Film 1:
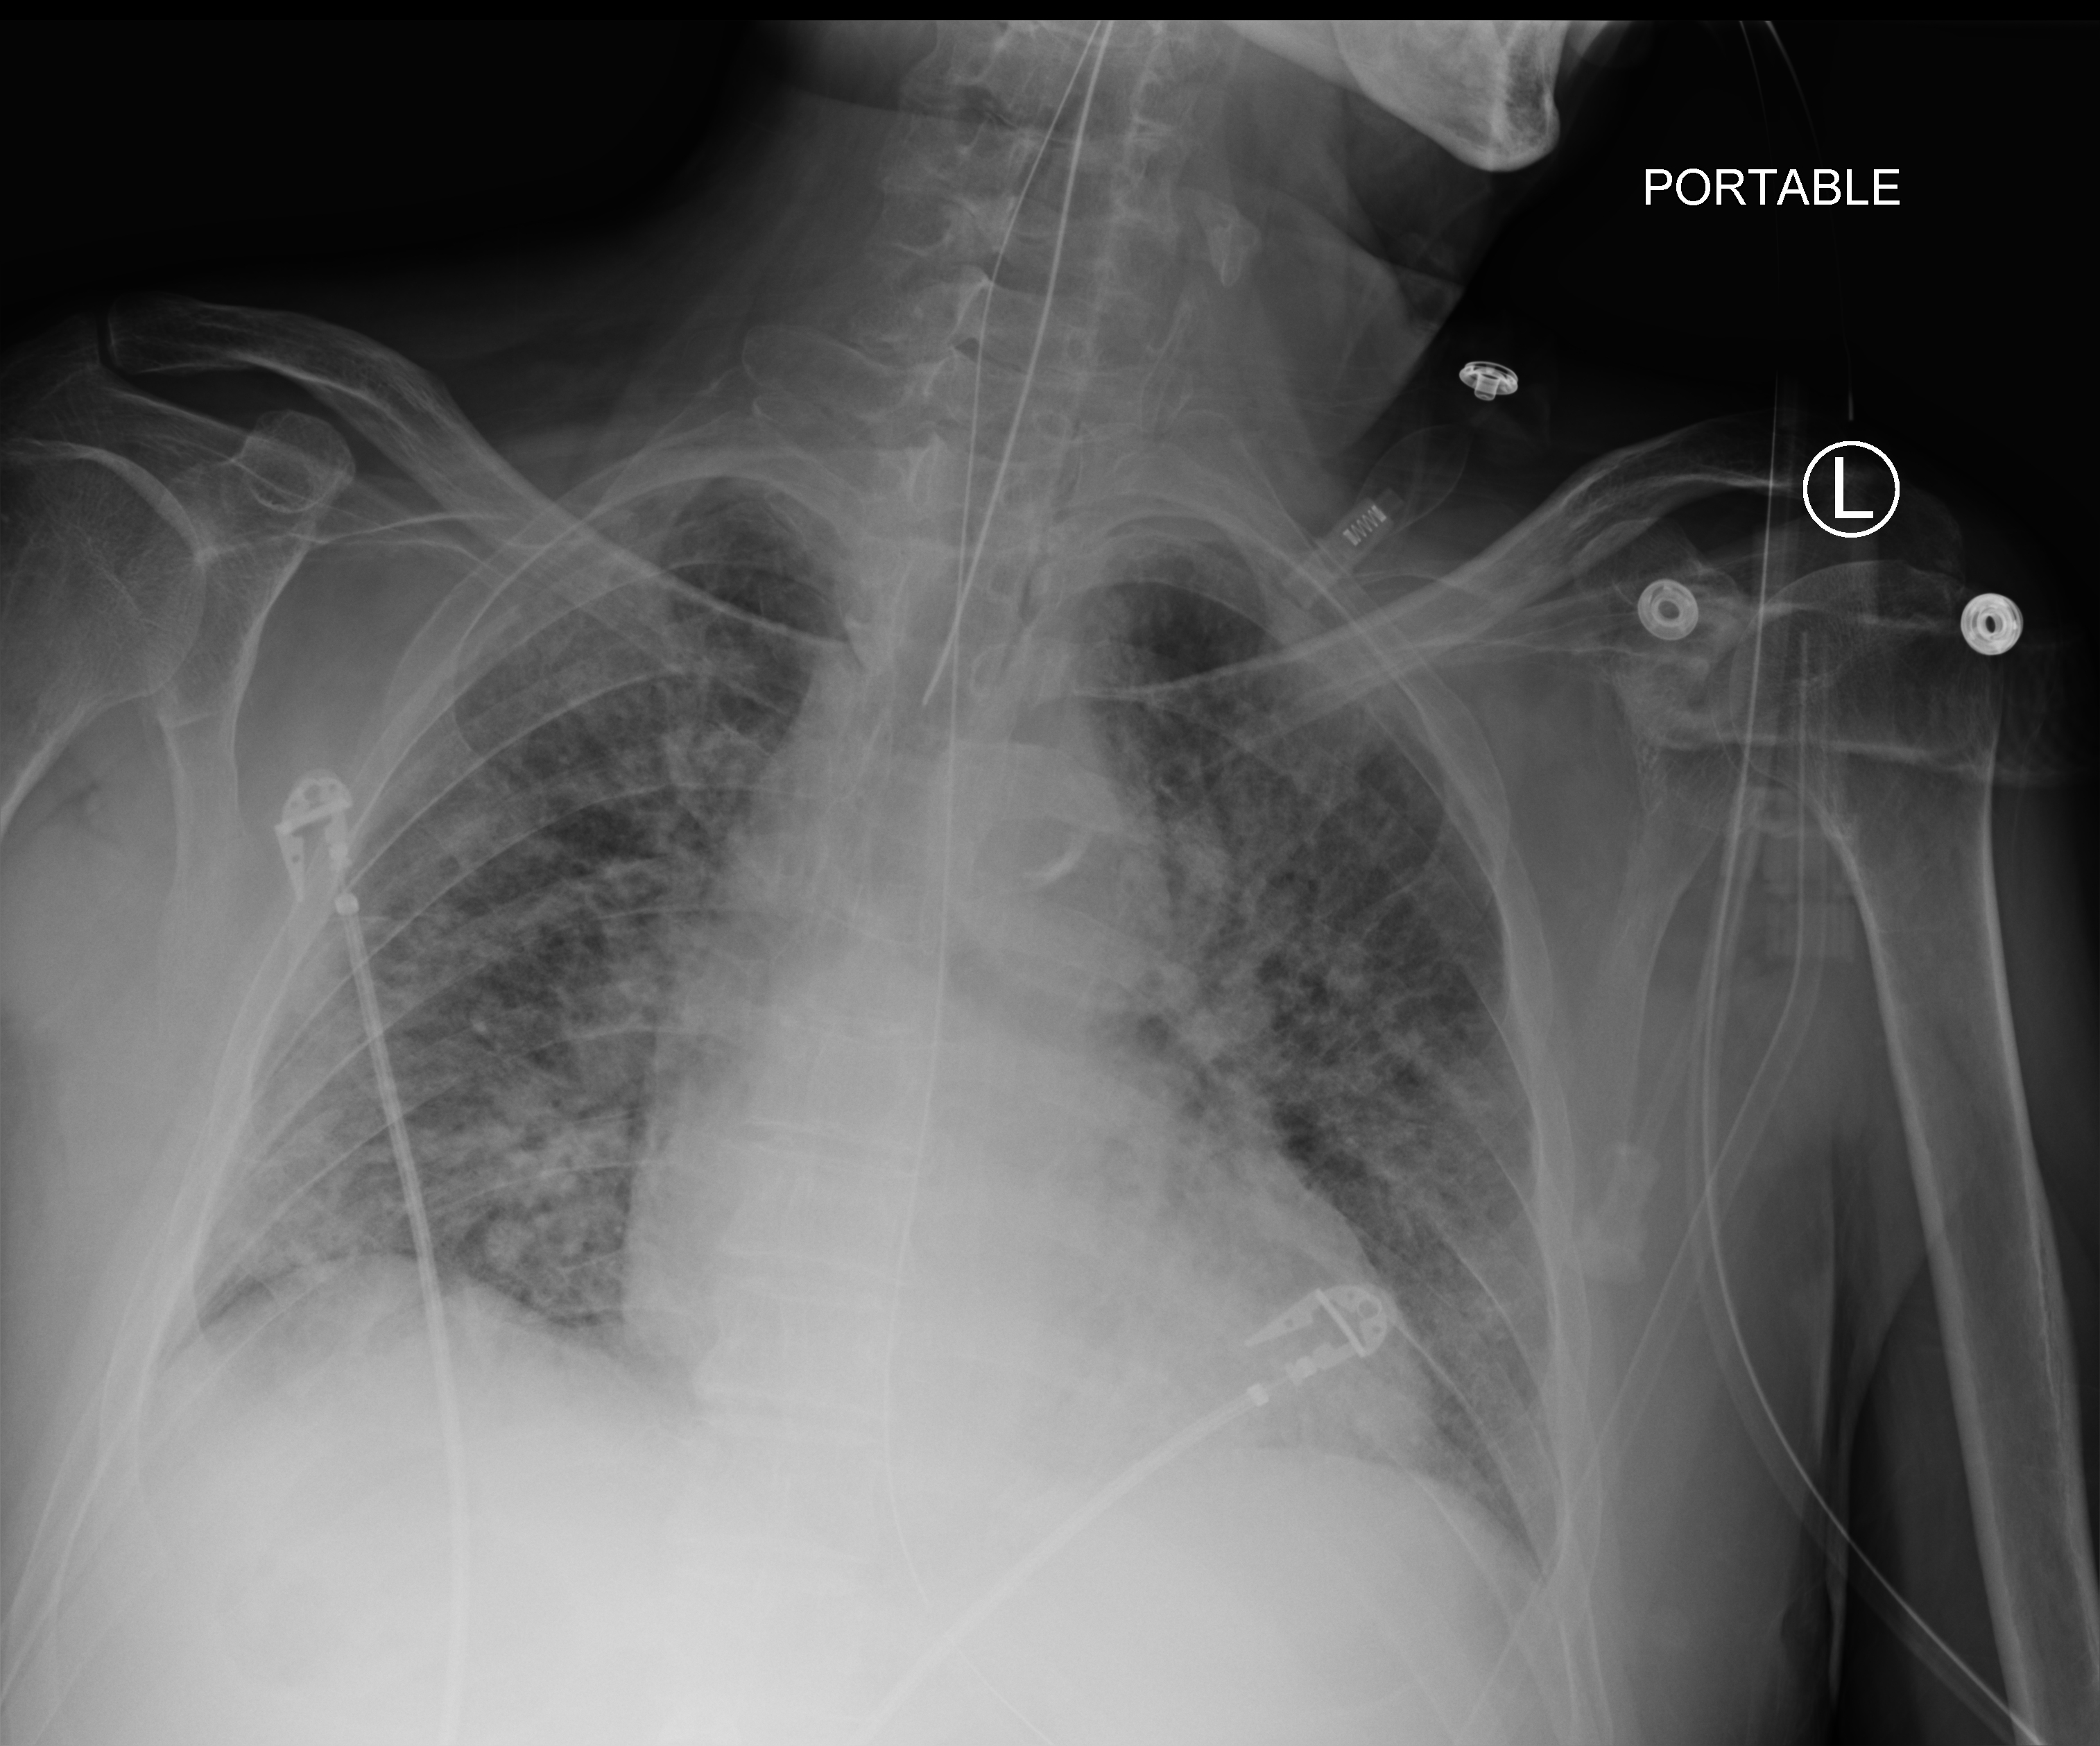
Frontal chest radiograph.
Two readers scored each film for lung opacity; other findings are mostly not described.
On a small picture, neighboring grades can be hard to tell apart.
Right lung: mixed opacity, mostly ground-glass, involving over 75%. Left lung: one reader saw mixed opacity, mostly ground-glass, involving over 75%; the other saw mixed opacity, mostly consolidation, involving over 75%.
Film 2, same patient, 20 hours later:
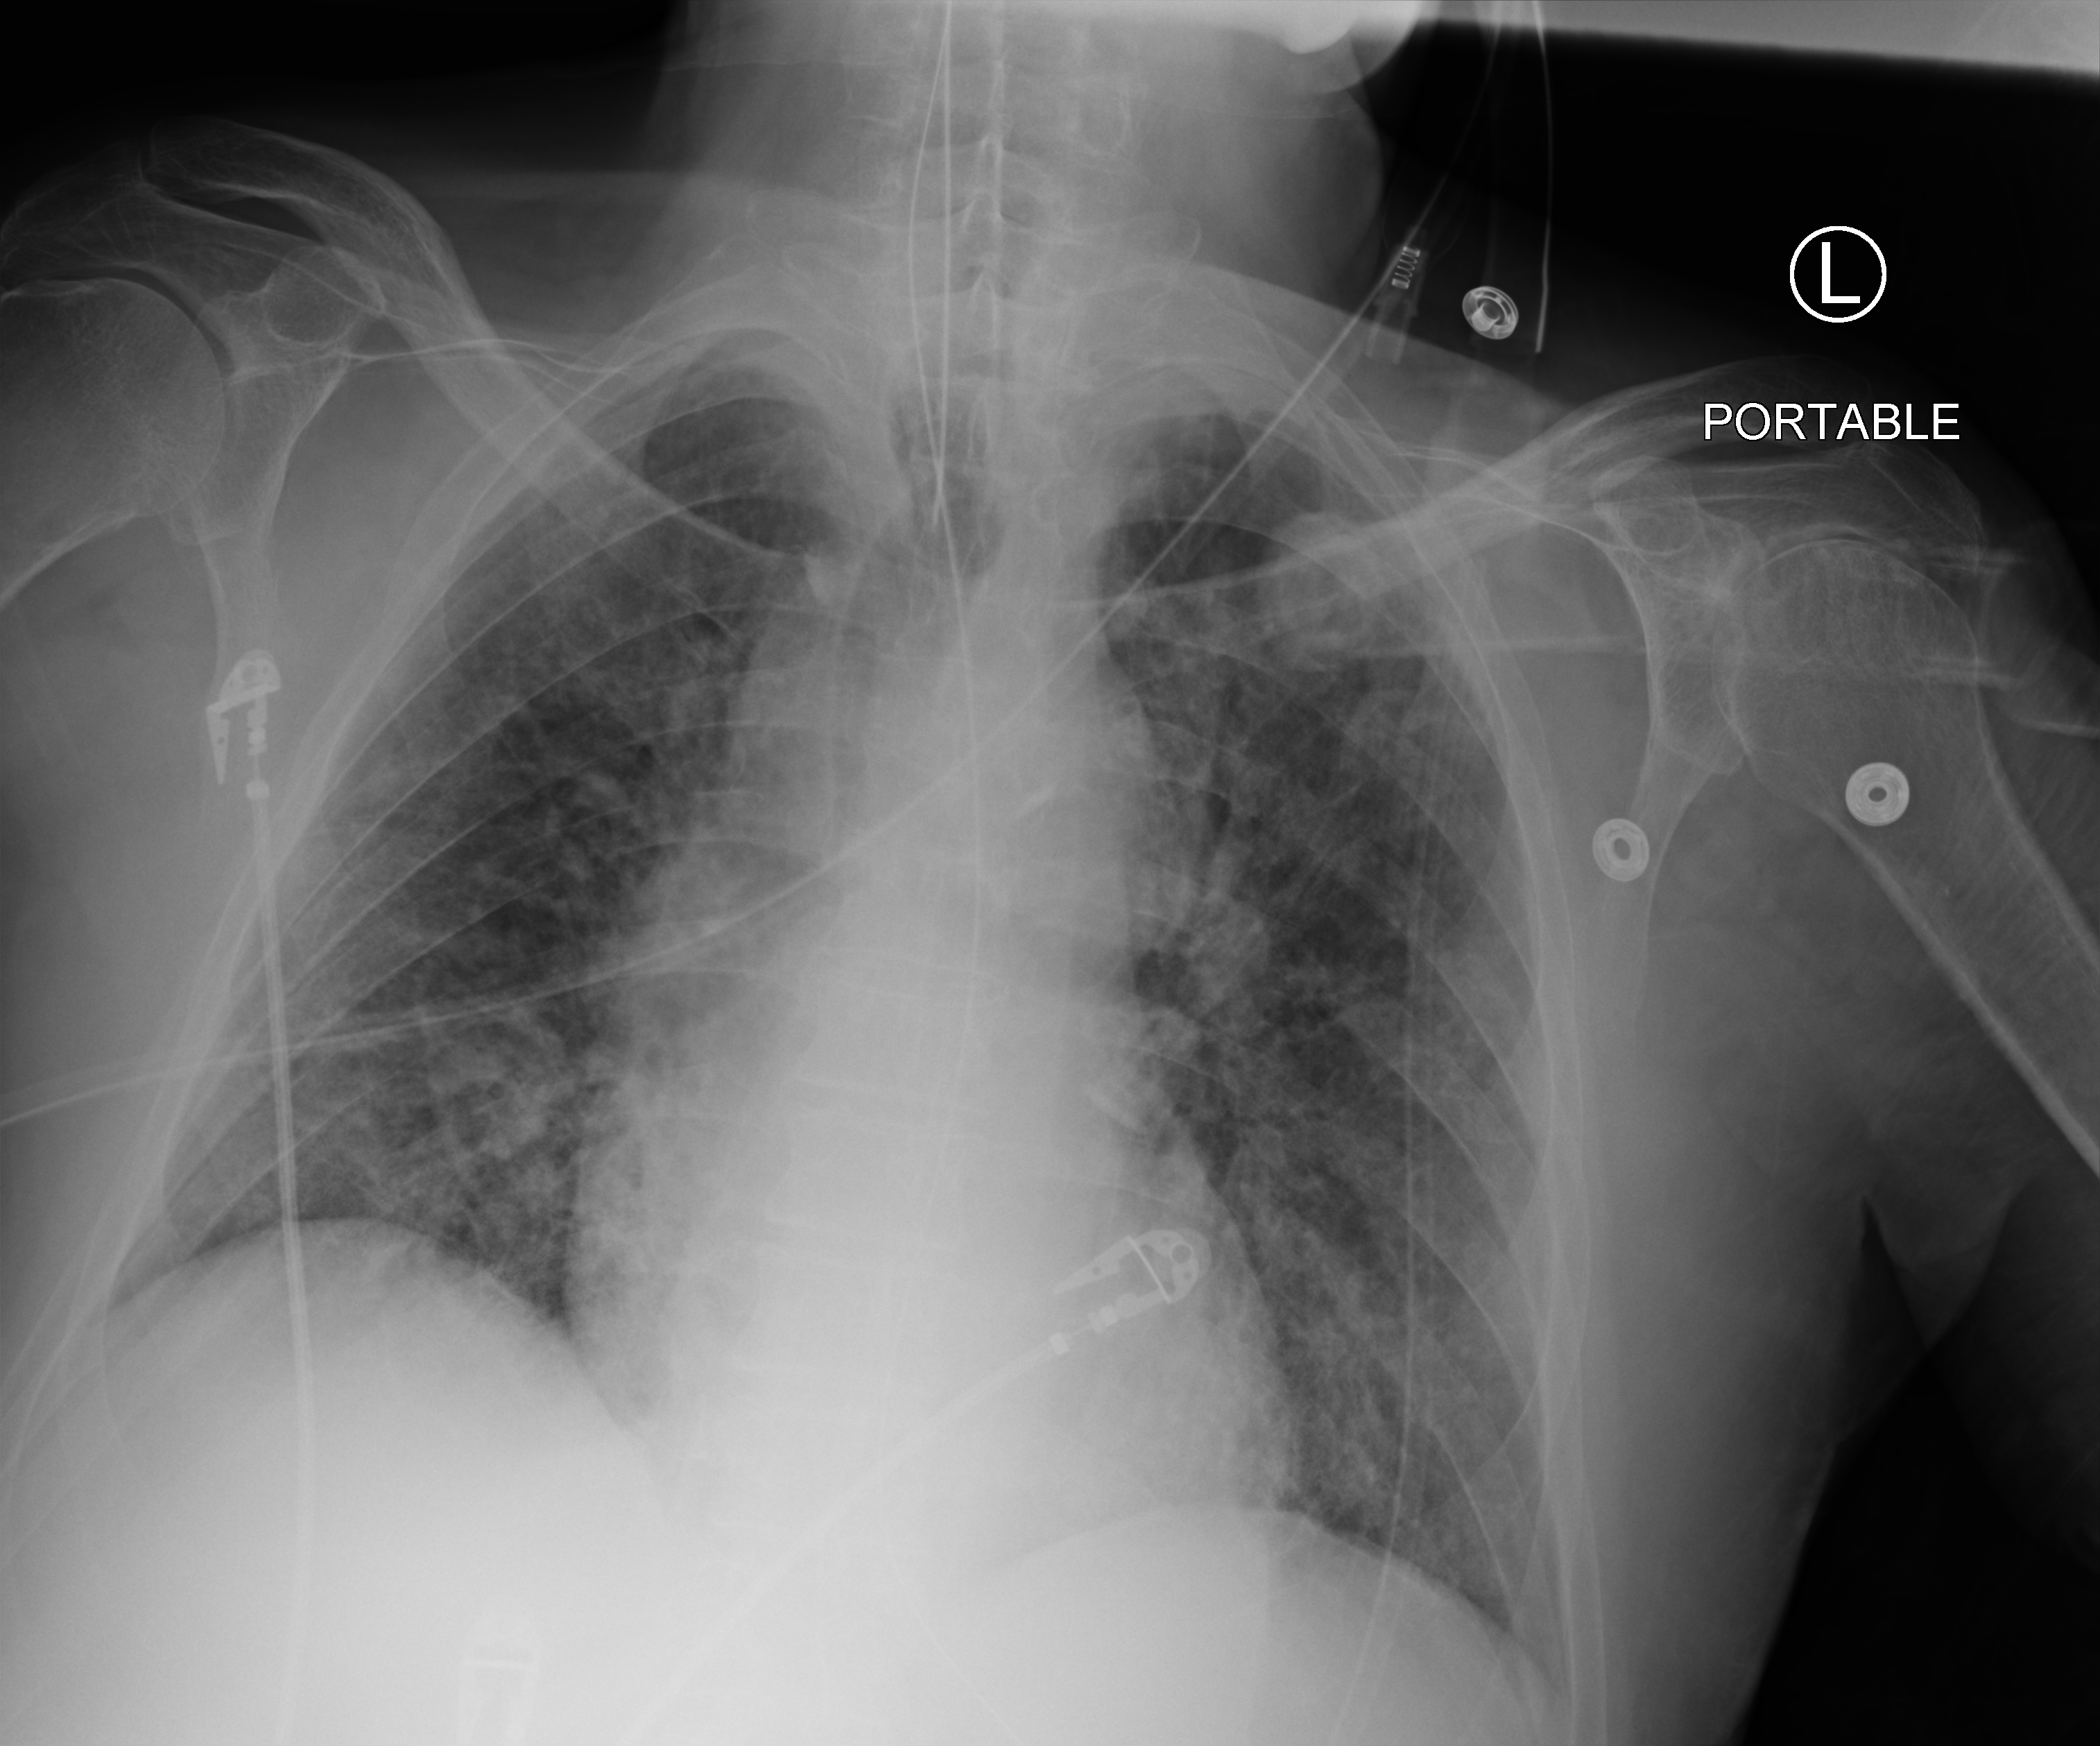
Right lung: mixed opacity, mostly ground-glass, involving 51–75%. Left lung: mixed opacity, mostly ground-glass, involving 51–75%.
Mean total extent fell from 8 of 8 on the first film to 6 on the last.